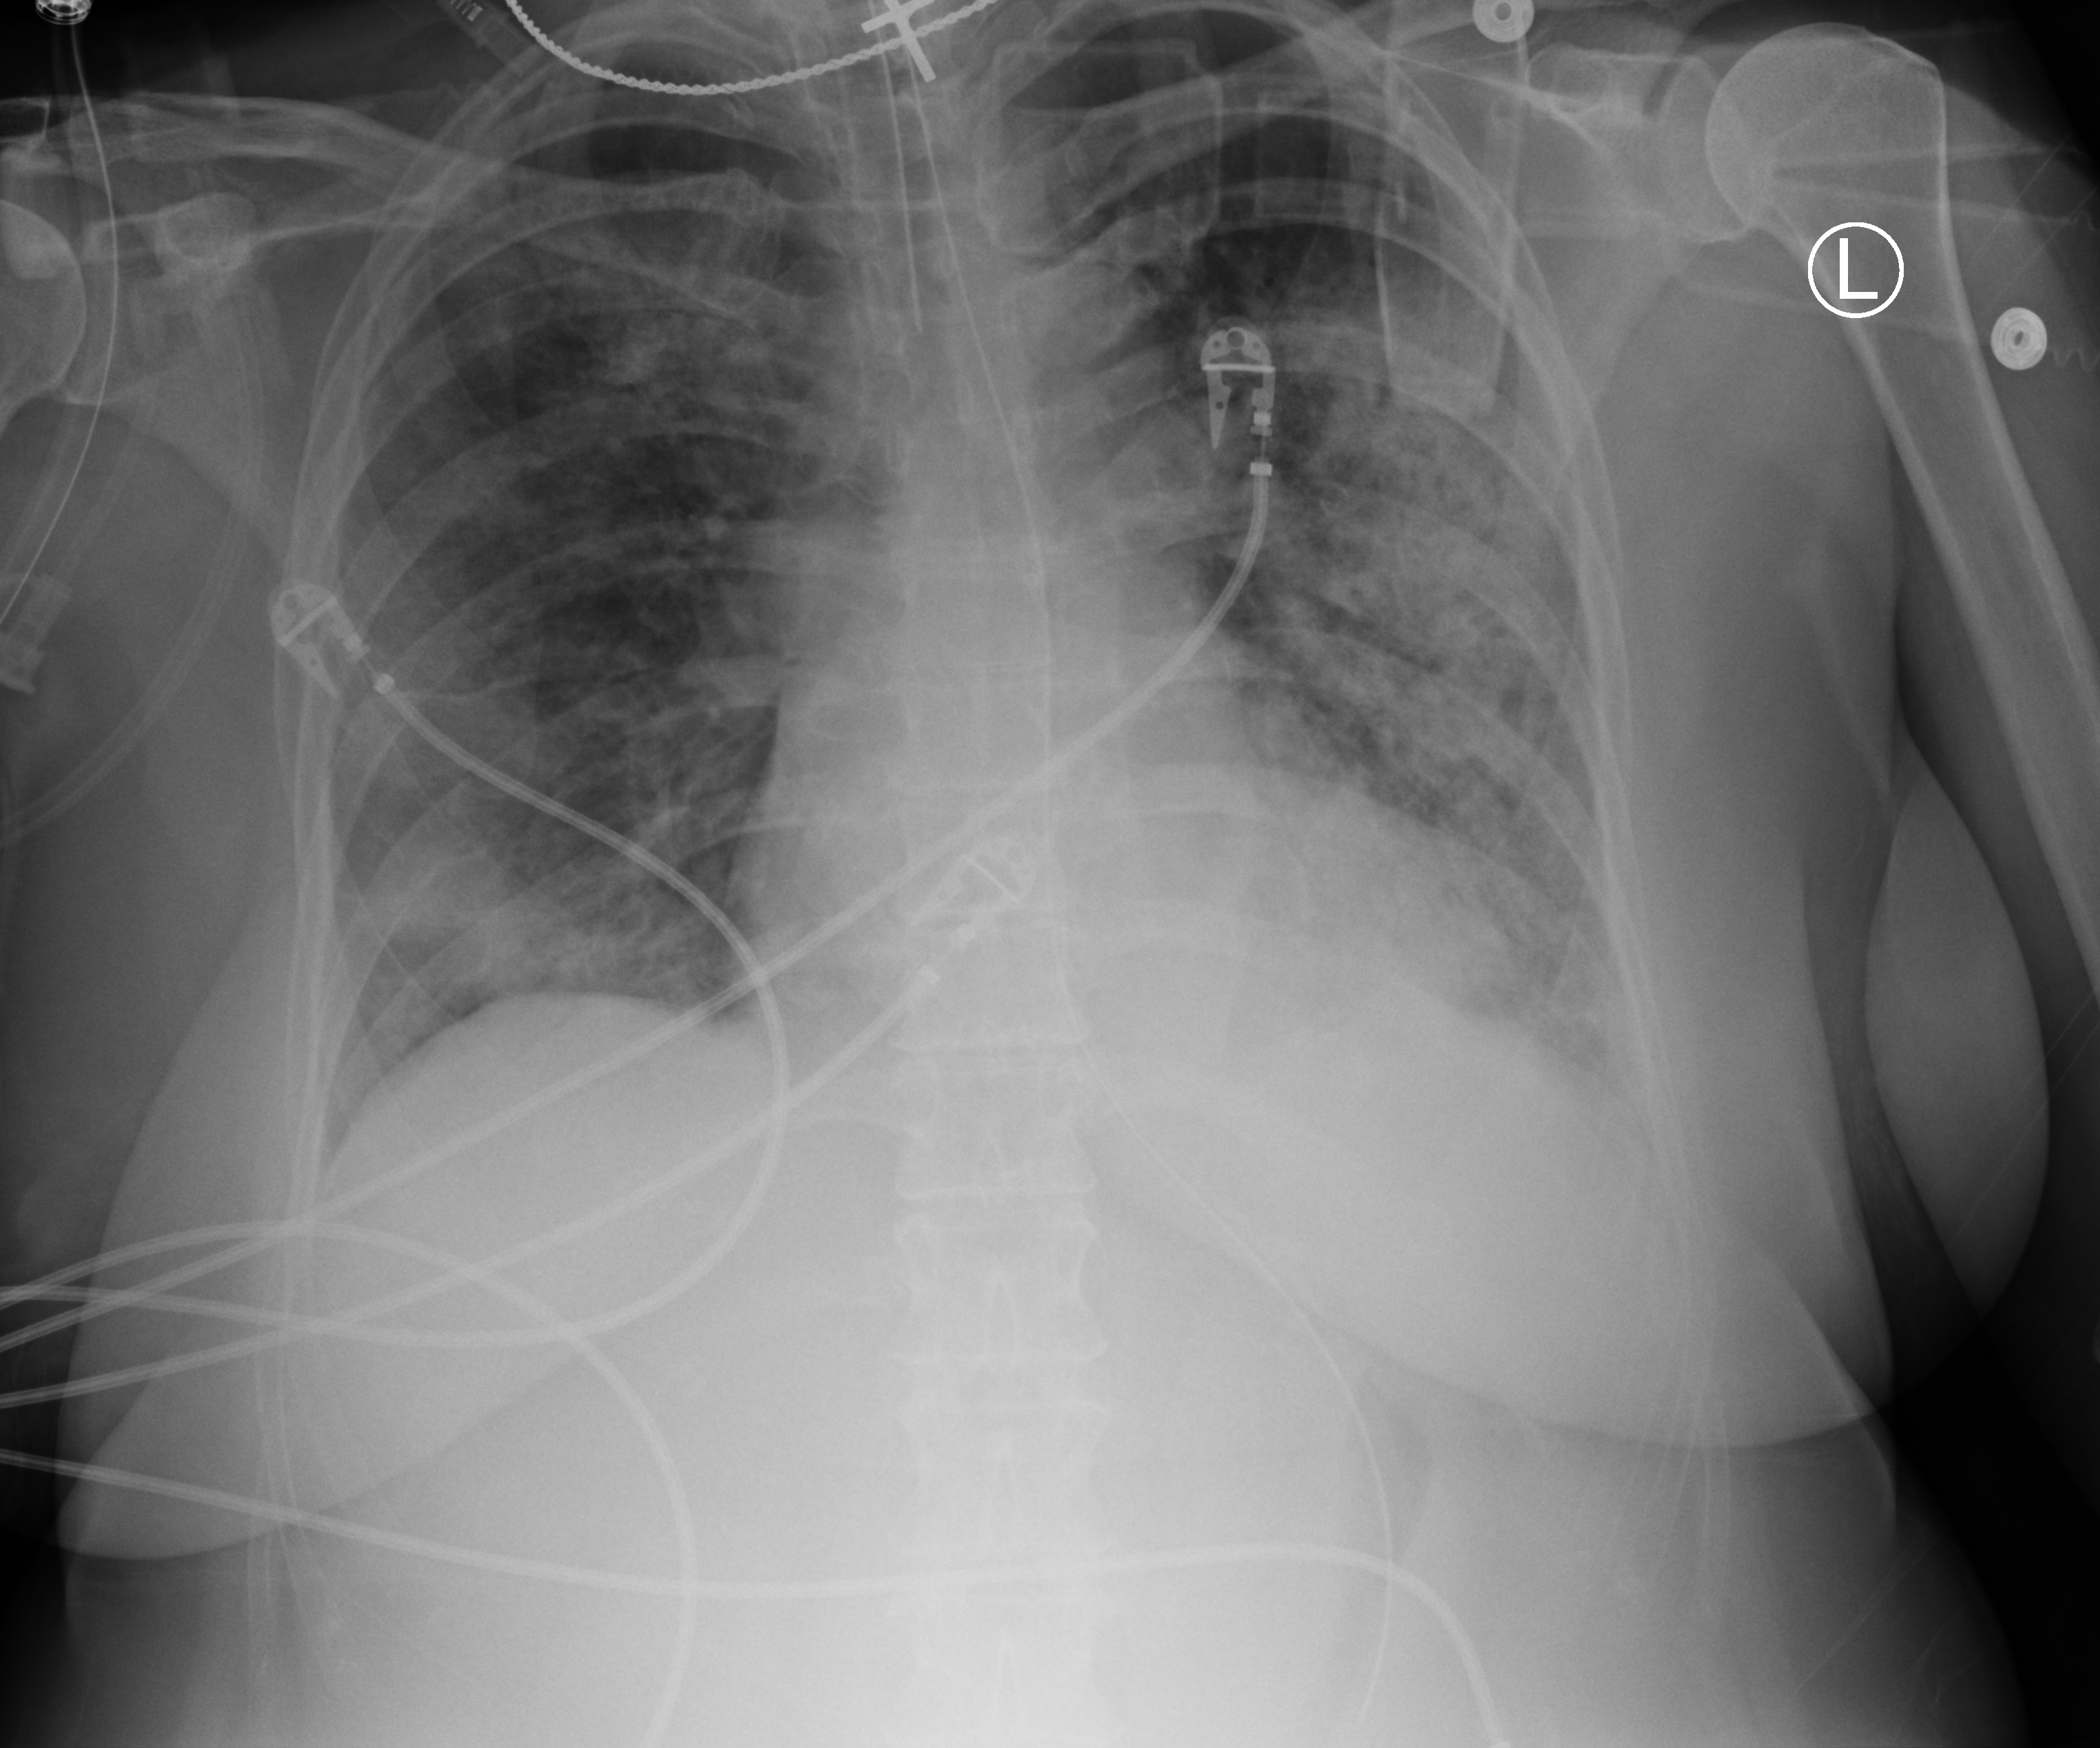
Chest X-ray, frontal view.
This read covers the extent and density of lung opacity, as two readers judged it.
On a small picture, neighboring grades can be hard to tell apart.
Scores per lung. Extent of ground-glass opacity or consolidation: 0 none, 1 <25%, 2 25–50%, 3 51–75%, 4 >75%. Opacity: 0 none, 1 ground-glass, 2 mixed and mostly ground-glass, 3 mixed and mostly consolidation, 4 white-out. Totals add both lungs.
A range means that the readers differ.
Right lung extent 3–4, opacity 2–3; left lung extent 3–4, opacity 3. Mean totals: extent 7 of 8, opacity 5.5 of 8.